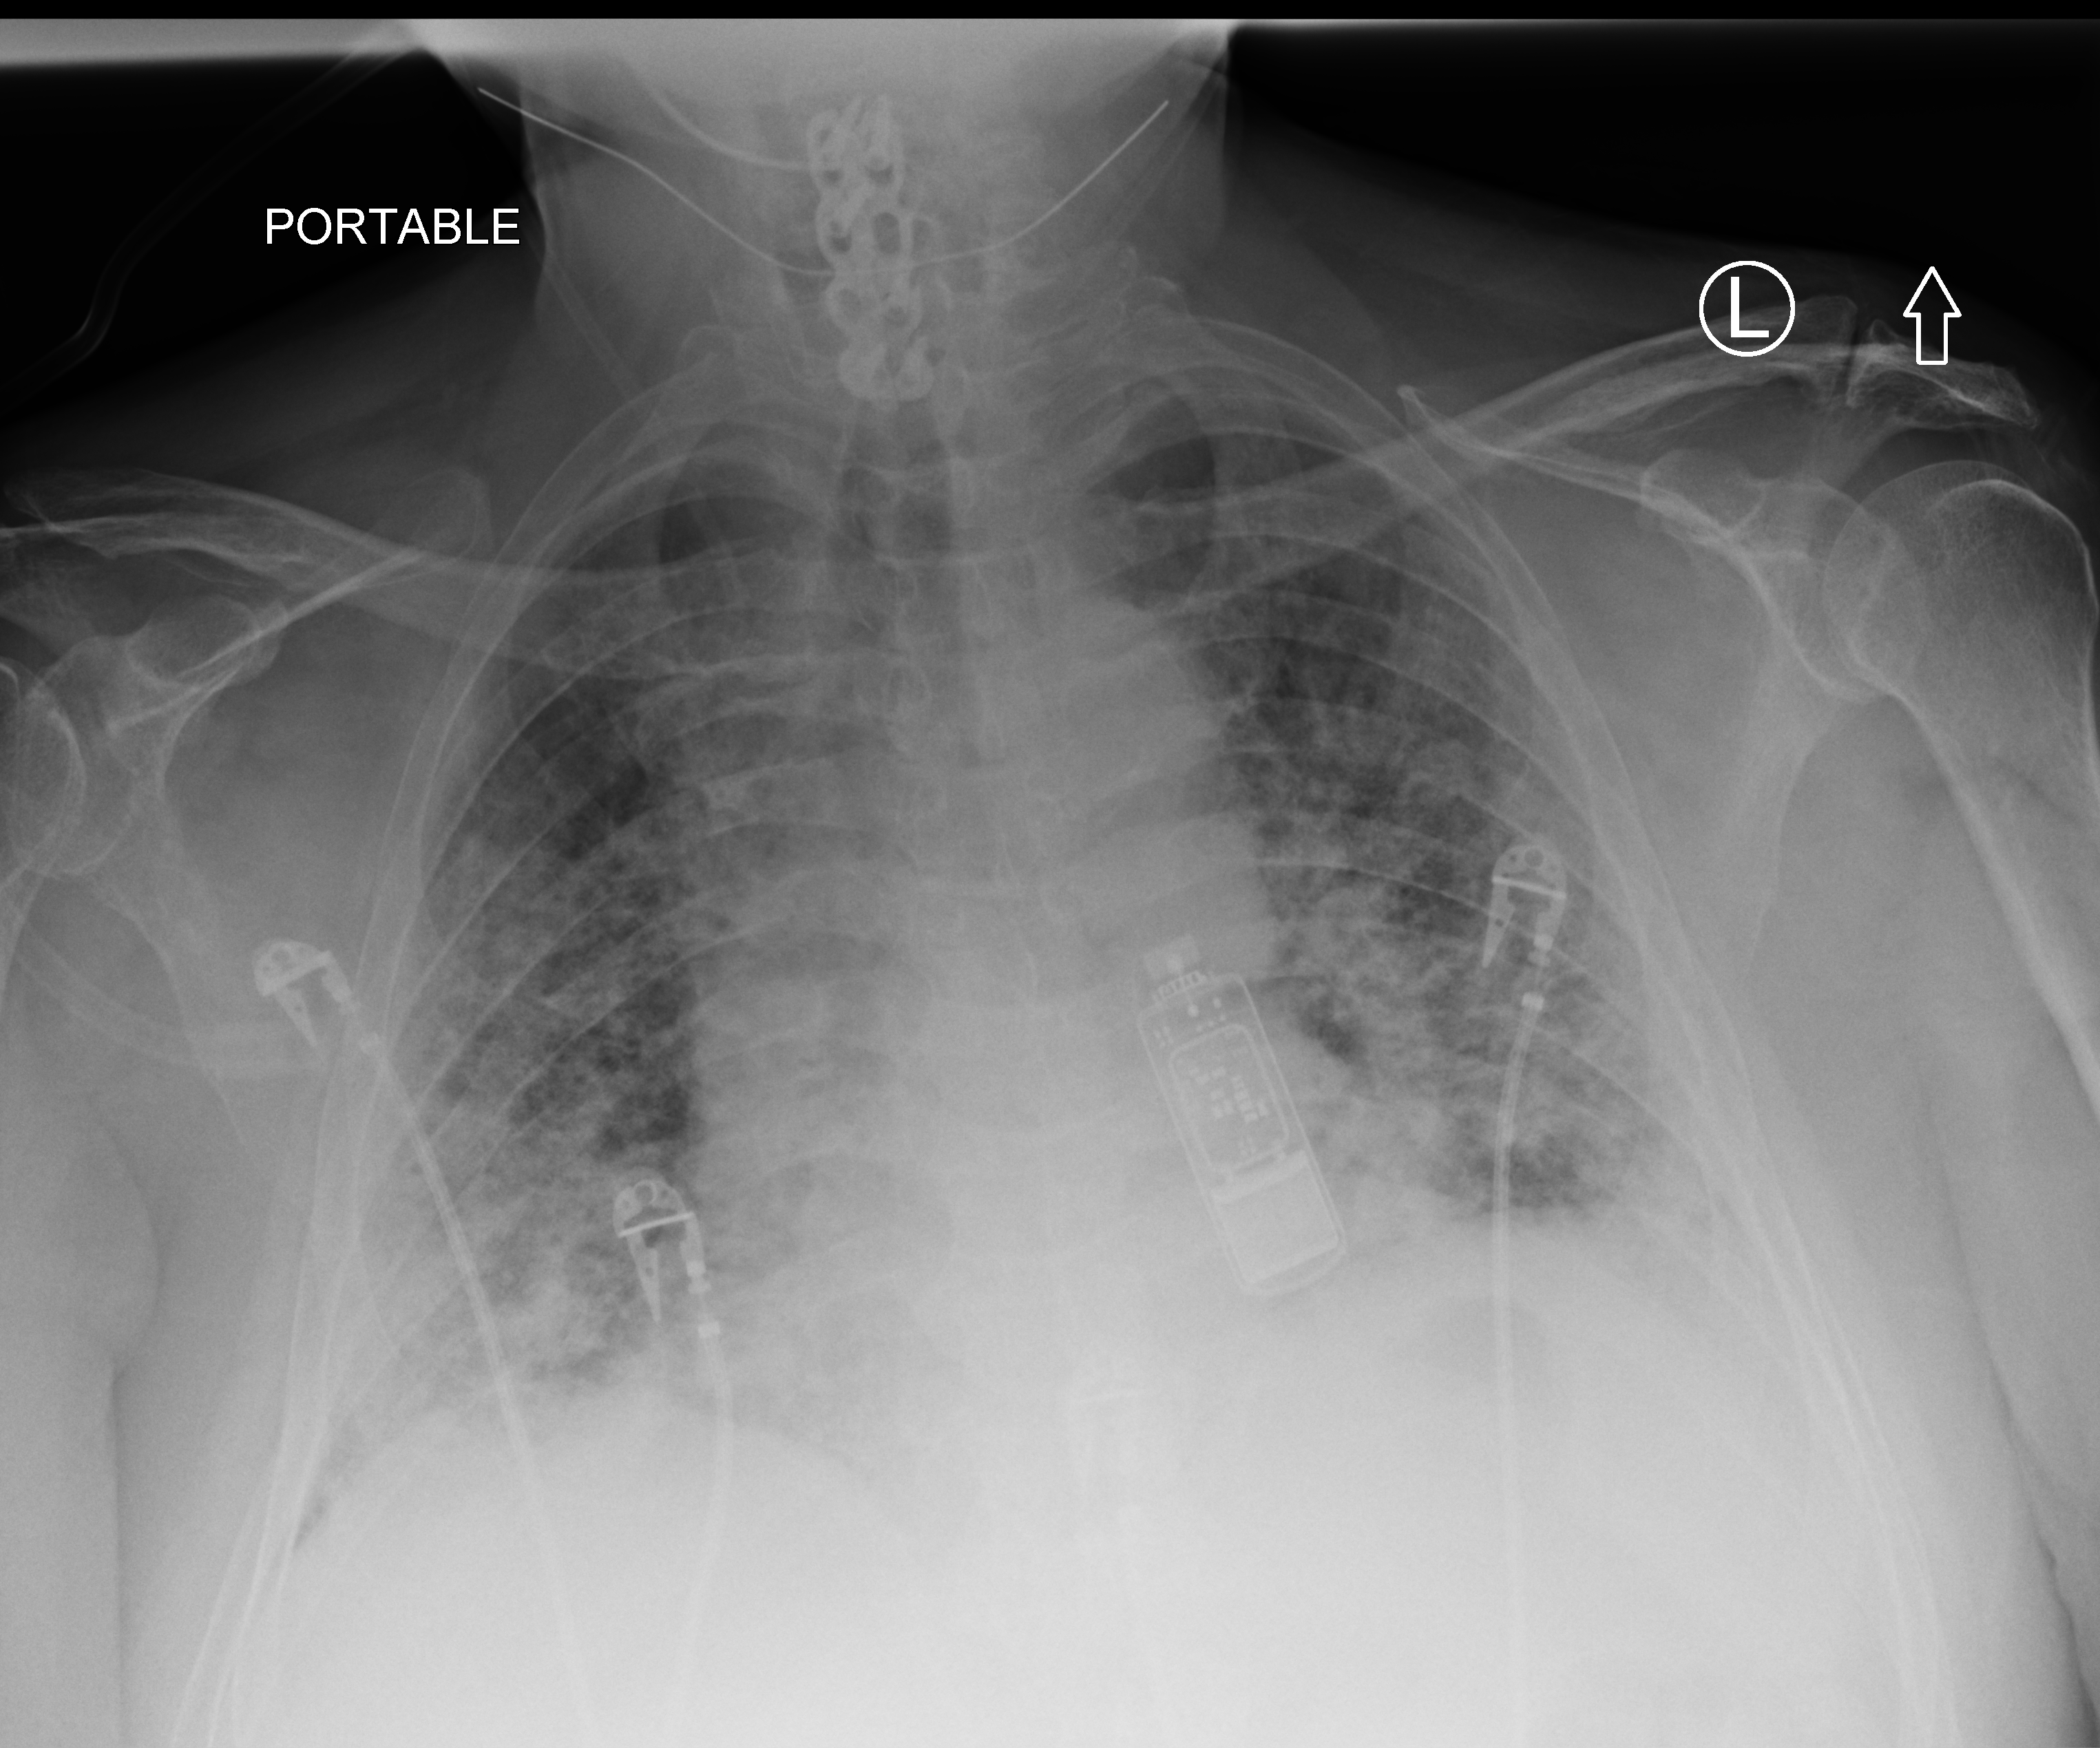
Frontal chest radiograph.
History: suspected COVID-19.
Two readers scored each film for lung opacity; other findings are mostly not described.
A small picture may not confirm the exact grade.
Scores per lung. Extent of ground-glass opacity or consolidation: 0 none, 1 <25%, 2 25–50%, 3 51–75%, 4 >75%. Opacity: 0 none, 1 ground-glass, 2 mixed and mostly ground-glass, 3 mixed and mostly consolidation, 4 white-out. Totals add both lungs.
Reader 1: extent right 4, left 4 (total 8); opacity right 2, left 2 (total 4).
Reader 2: extent right 4, left 4 (total 8); opacity right 2, left 2 (total 4).